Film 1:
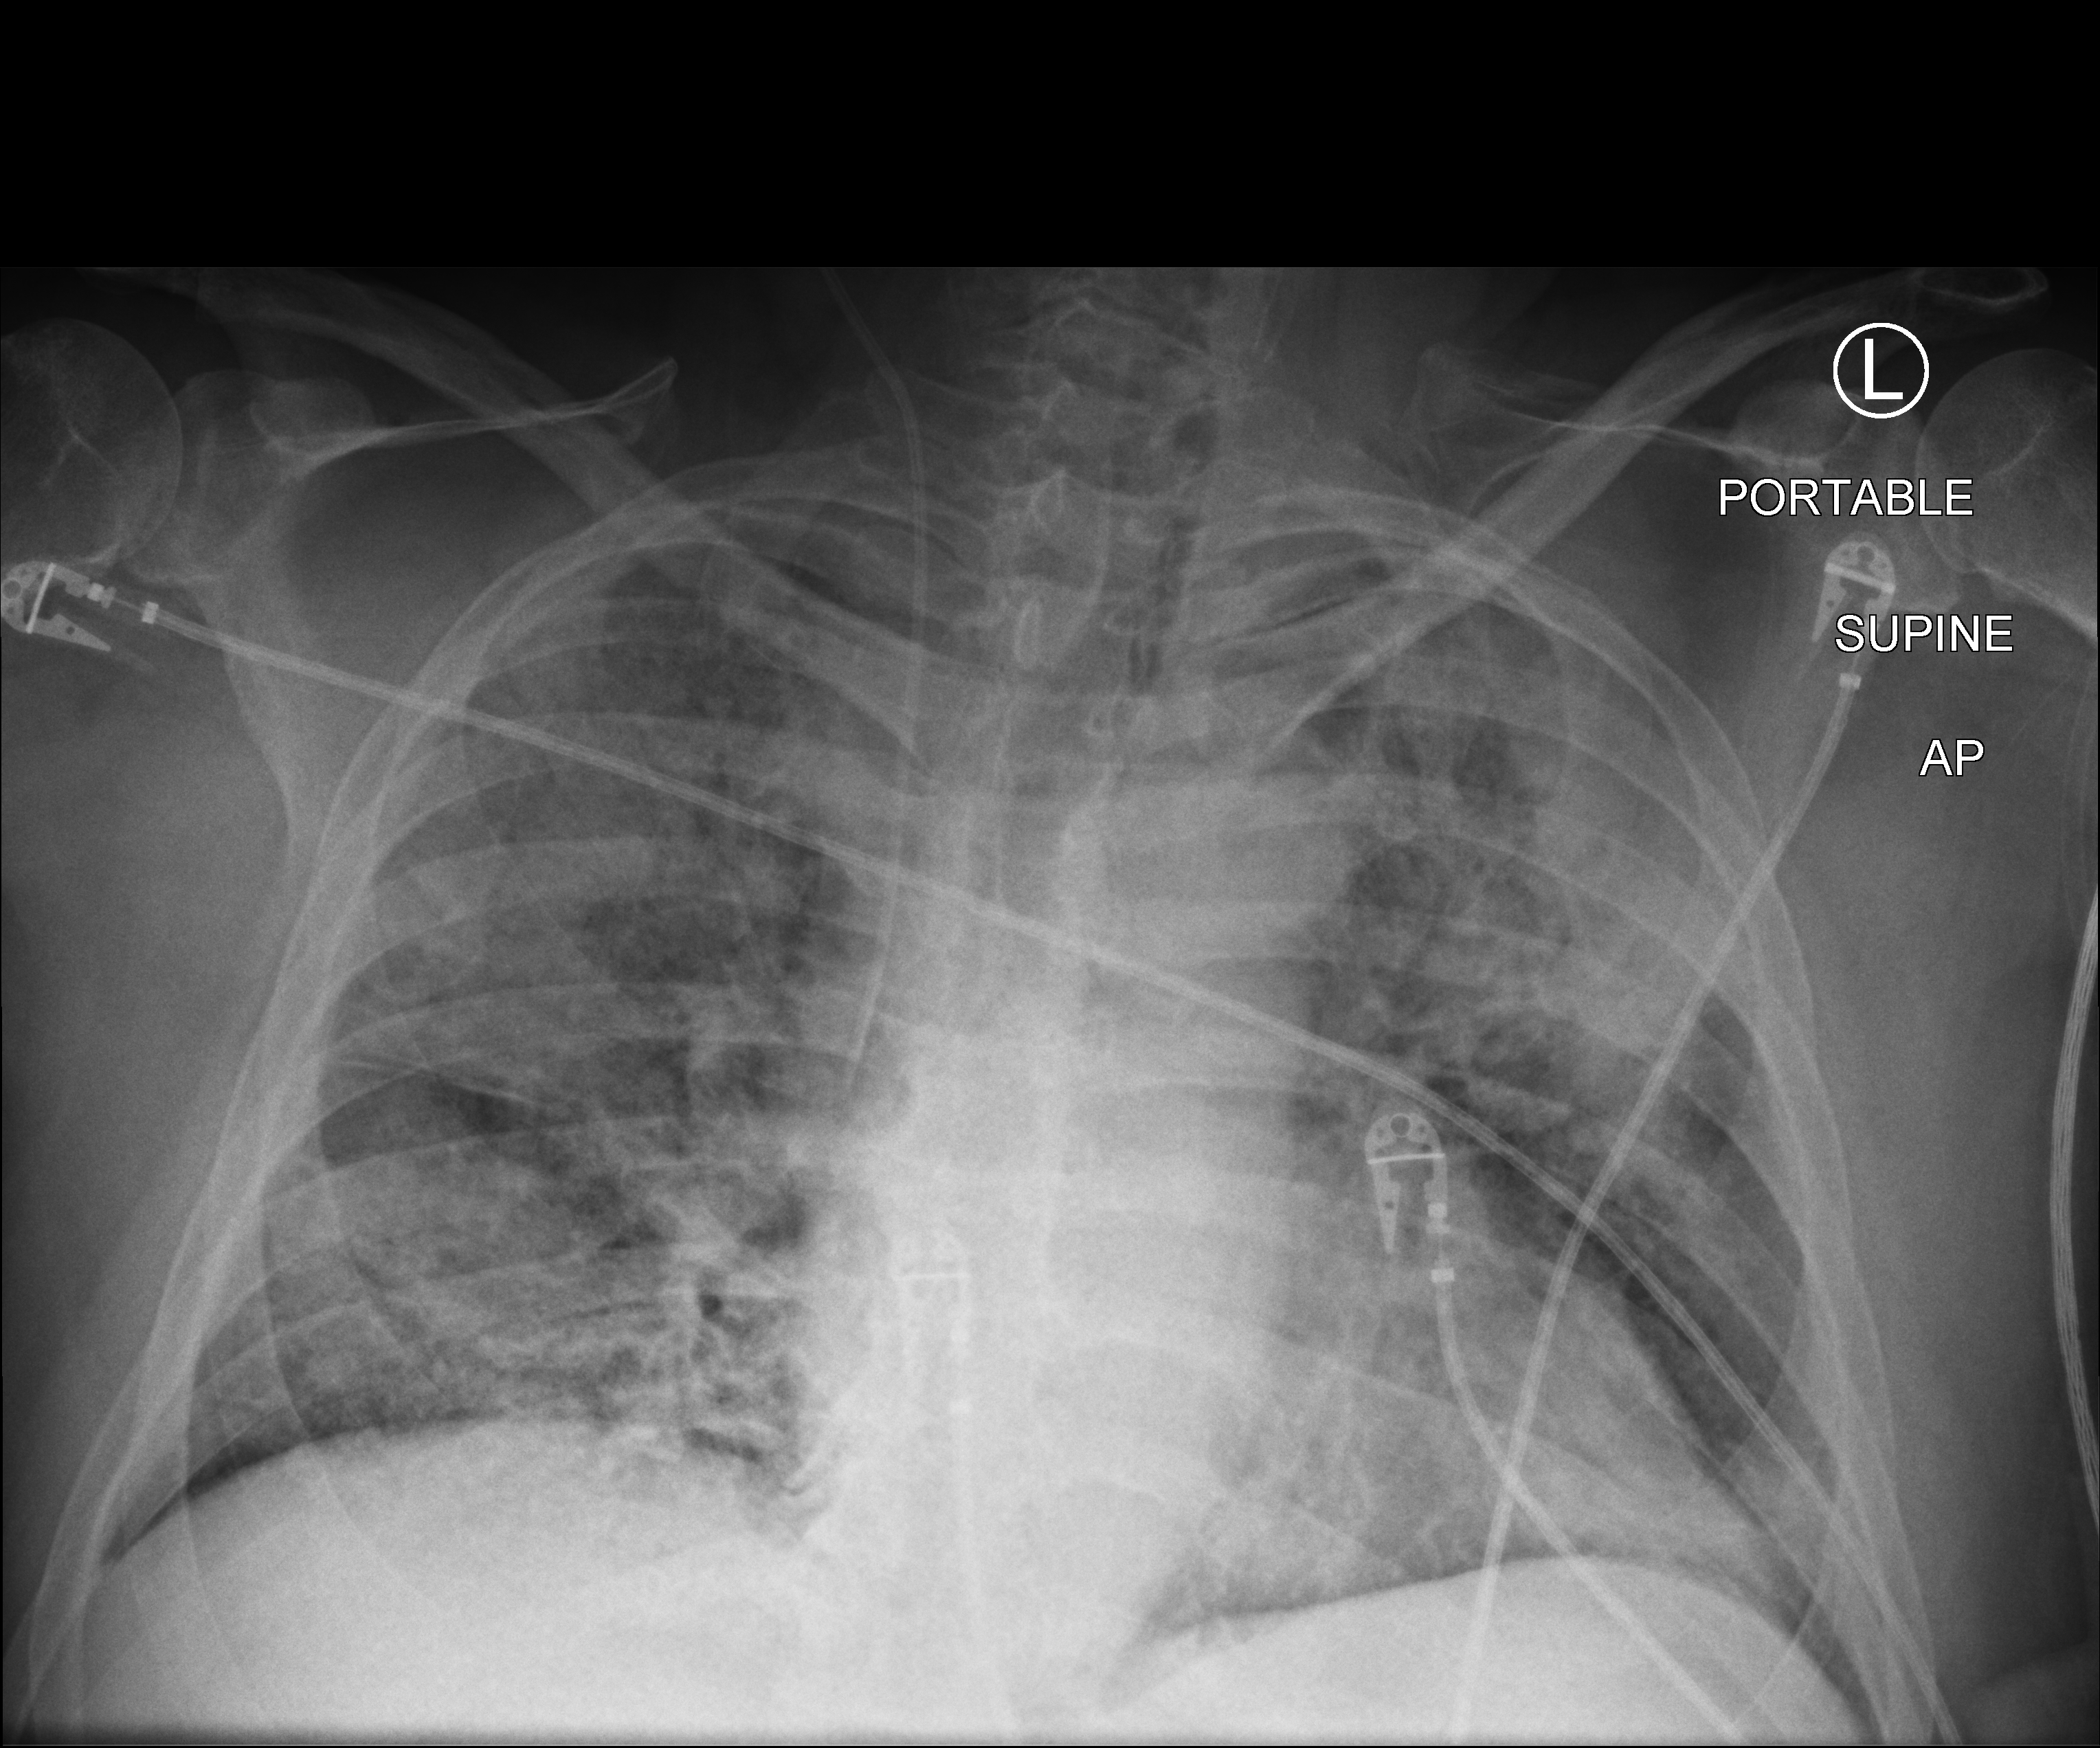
Frontal chest film.
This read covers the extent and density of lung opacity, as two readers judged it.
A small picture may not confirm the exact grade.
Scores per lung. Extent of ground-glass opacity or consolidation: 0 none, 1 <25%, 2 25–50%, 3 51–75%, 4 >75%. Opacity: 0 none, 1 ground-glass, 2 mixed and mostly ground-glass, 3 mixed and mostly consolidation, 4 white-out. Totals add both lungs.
{"reads": [{"right_extent": 4, "right_opacity": 2, "left_extent": 3, "left_opacity": 2}, {"right_extent": 4, "right_opacity": 2, "left_extent": 4, "left_opacity": 2}]}
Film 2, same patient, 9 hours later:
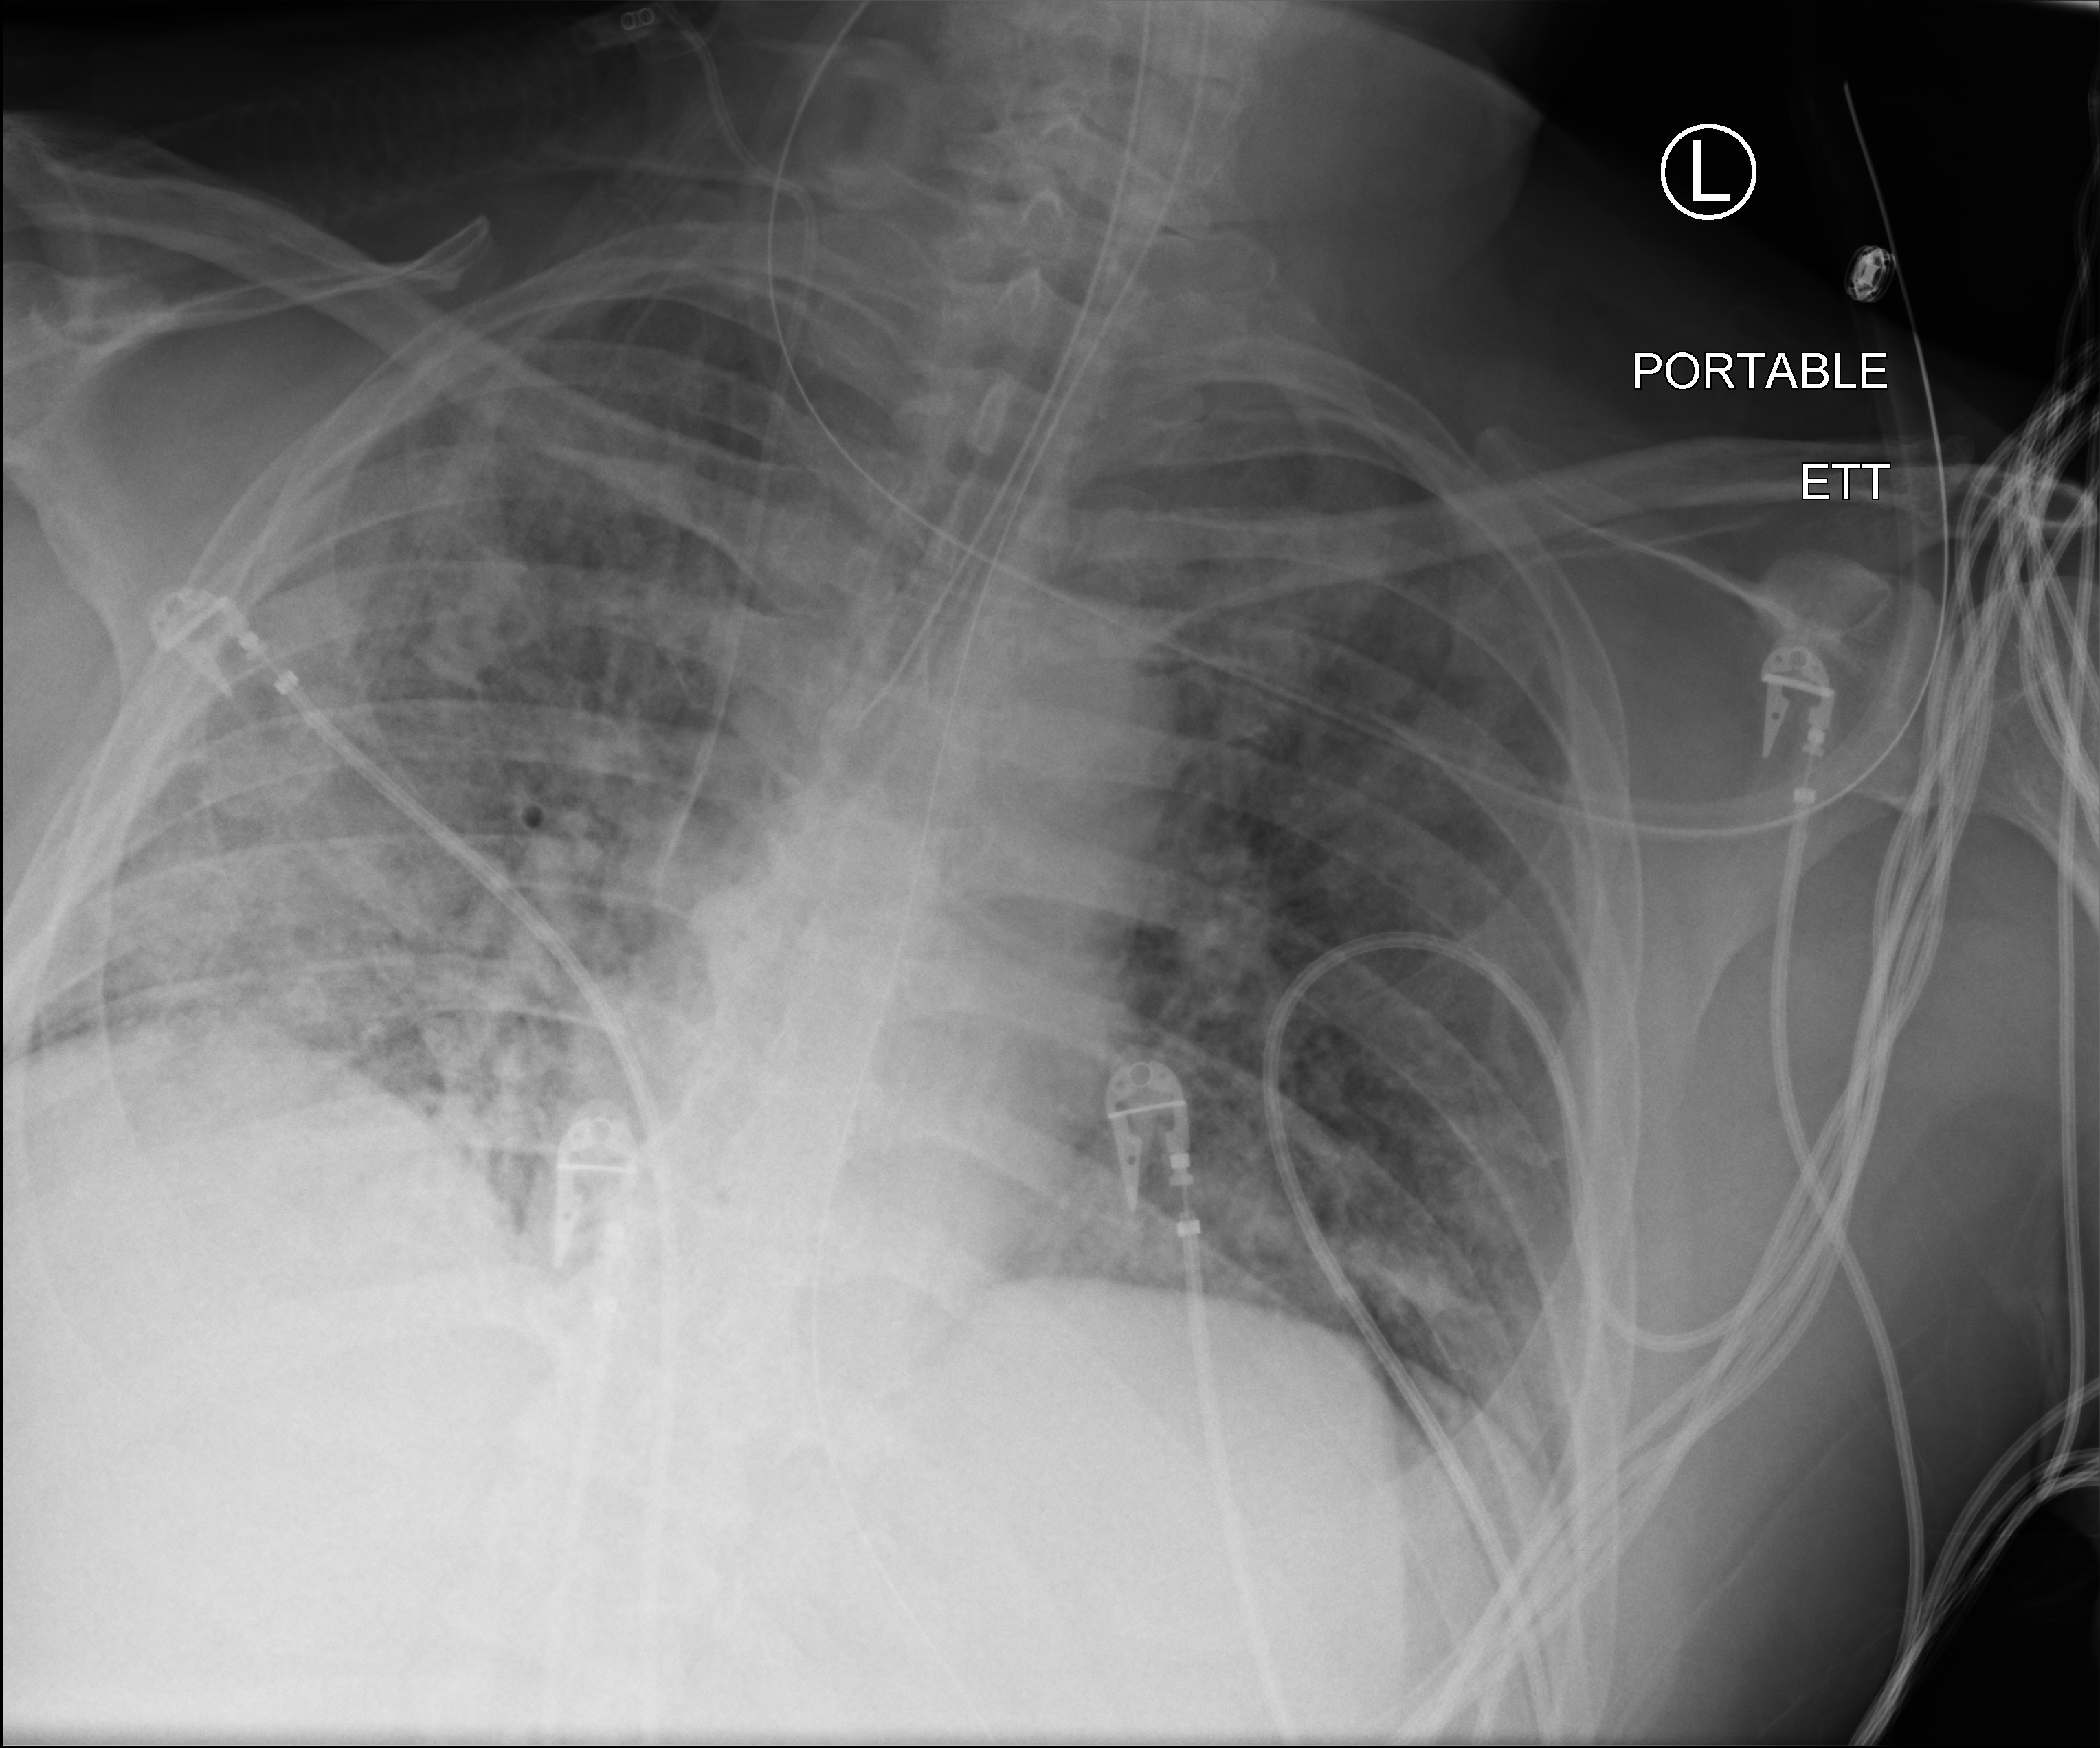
{"reads": [{"right_extent": 4, "right_opacity": 3, "left_extent": 4, "left_opacity": 2}, {"right_extent": 4, "right_opacity": 3, "left_extent": 4, "left_opacity": 2}]}
Mean total extent rose from 7.5 of 8 on the first film to 8 on the last.